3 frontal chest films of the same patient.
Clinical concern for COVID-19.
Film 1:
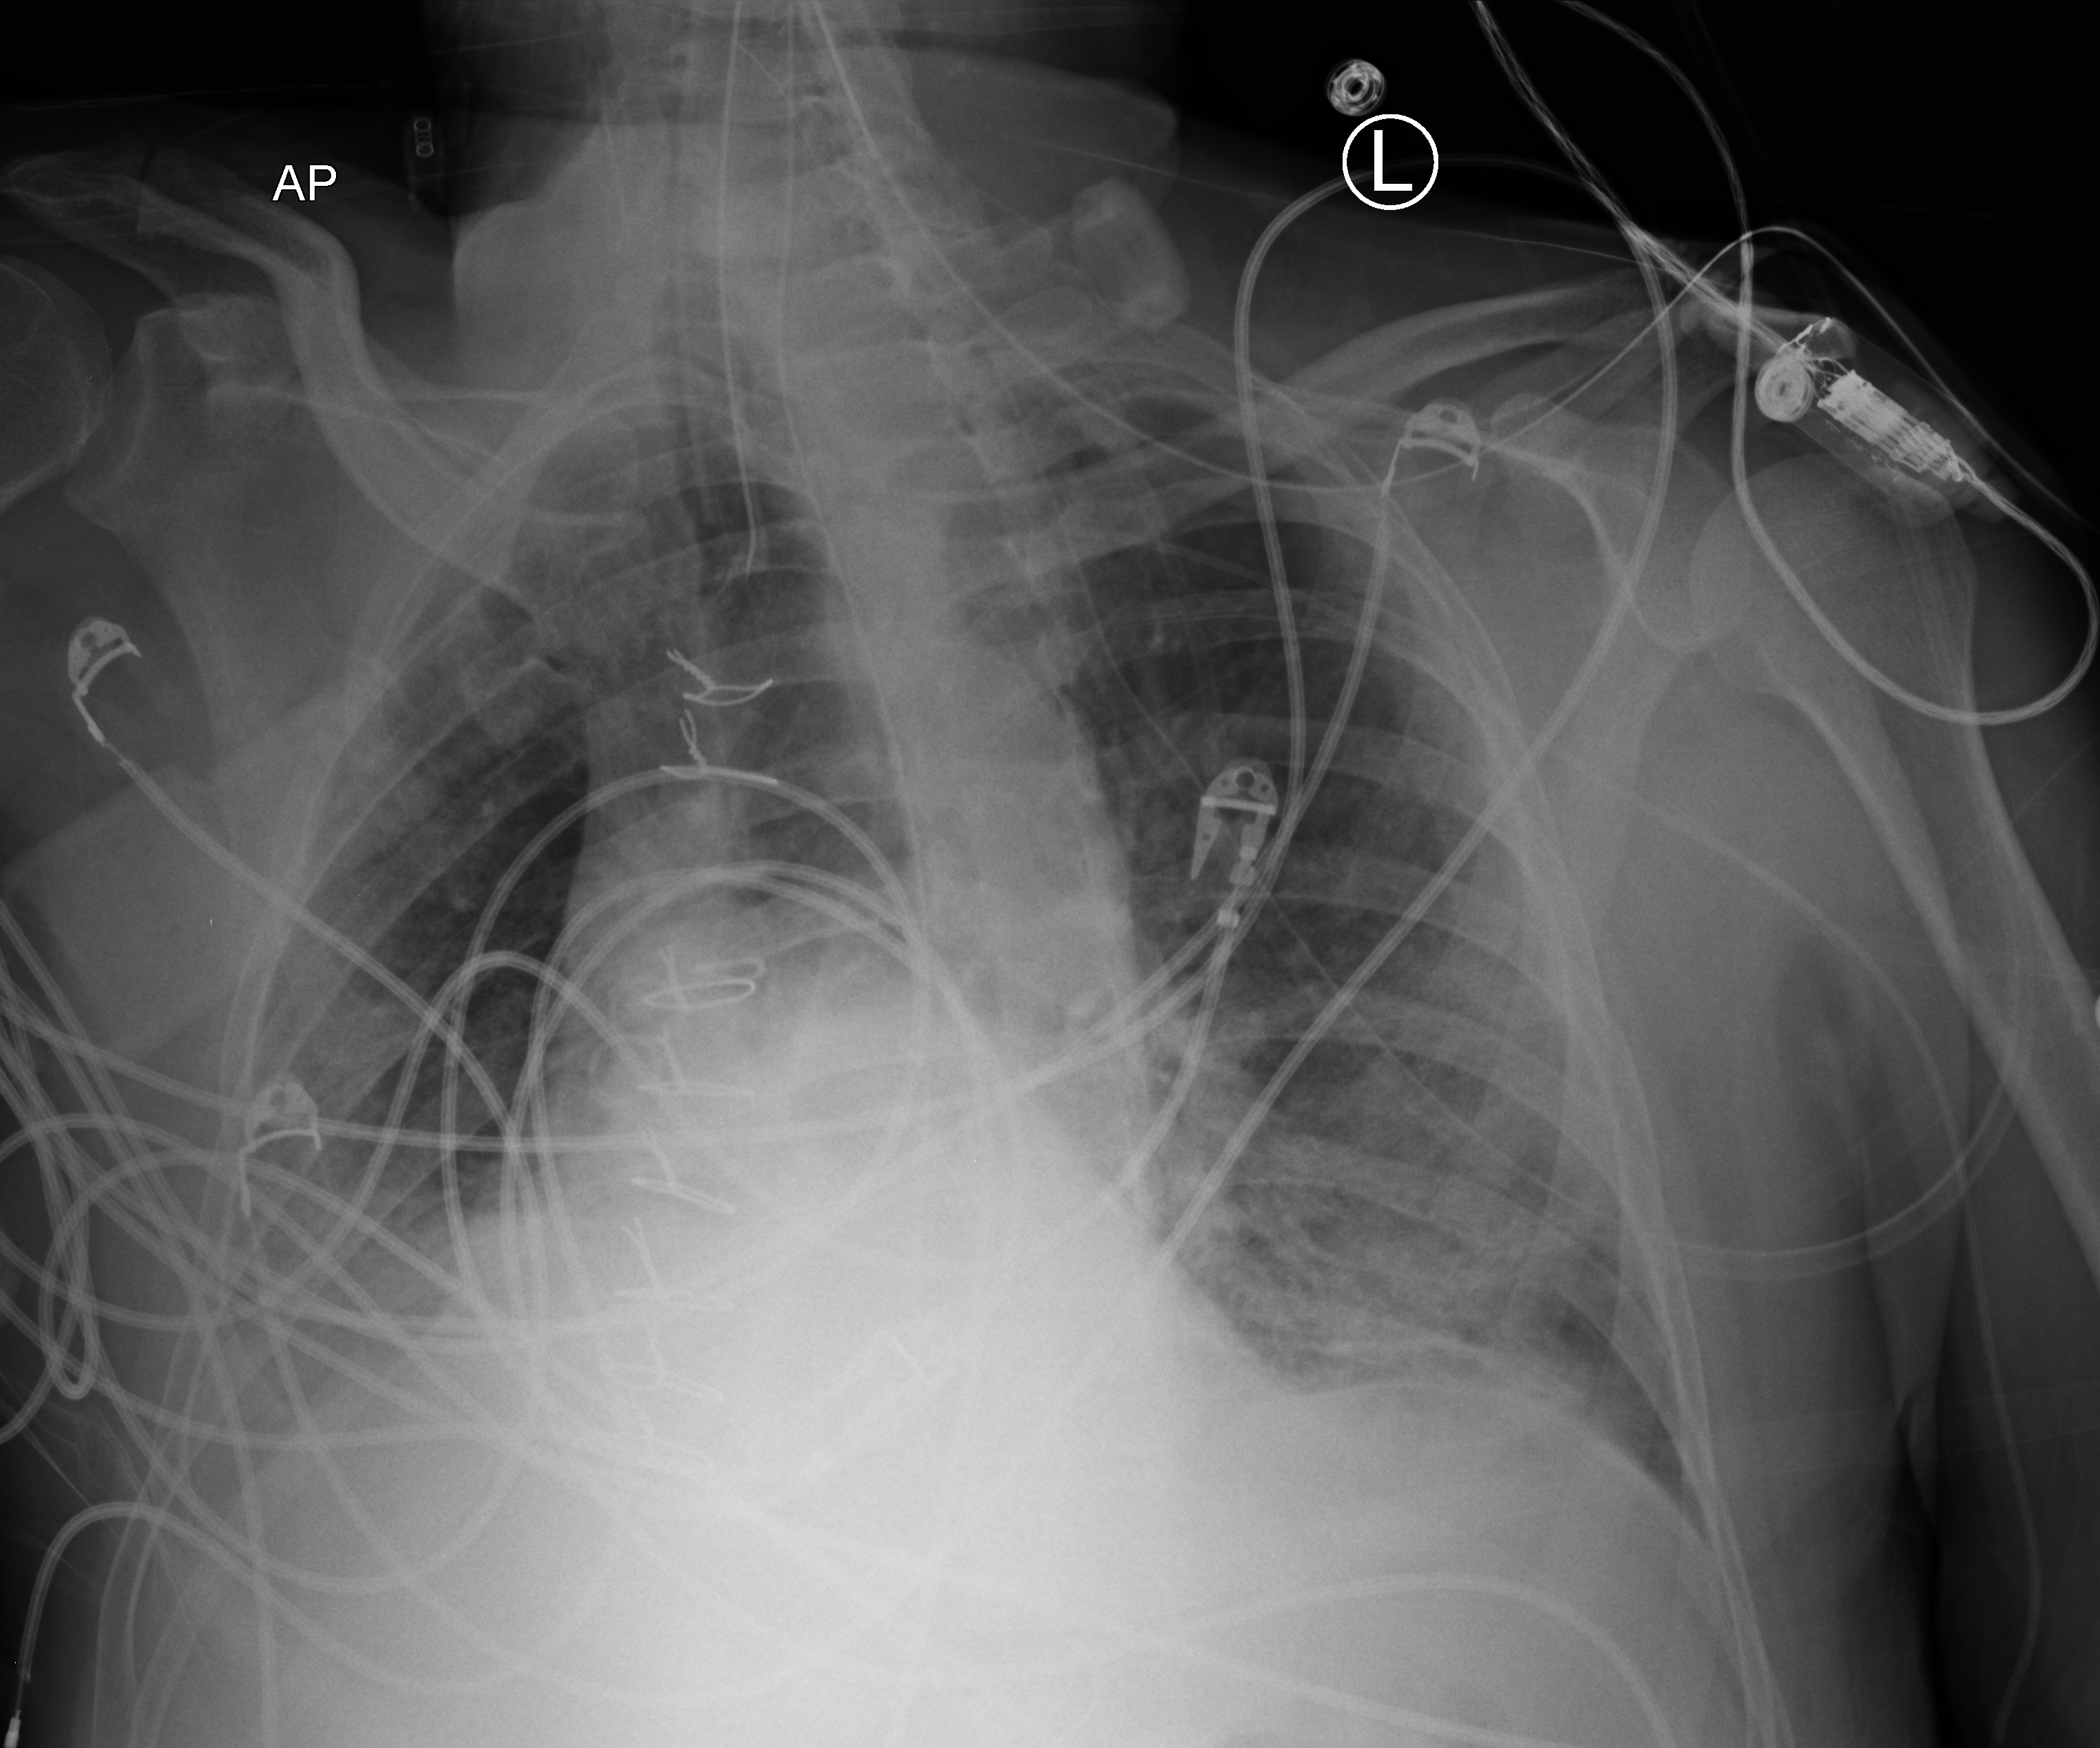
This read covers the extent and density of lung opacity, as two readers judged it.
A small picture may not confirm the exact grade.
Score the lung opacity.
Right lung: ground-glass opacity, involving 25–75% (readers differ). Left lung: one reader saw ground-glass opacity, involving 25–50%; the other saw mixed opacity, mostly ground-glass, involving 25–50%.
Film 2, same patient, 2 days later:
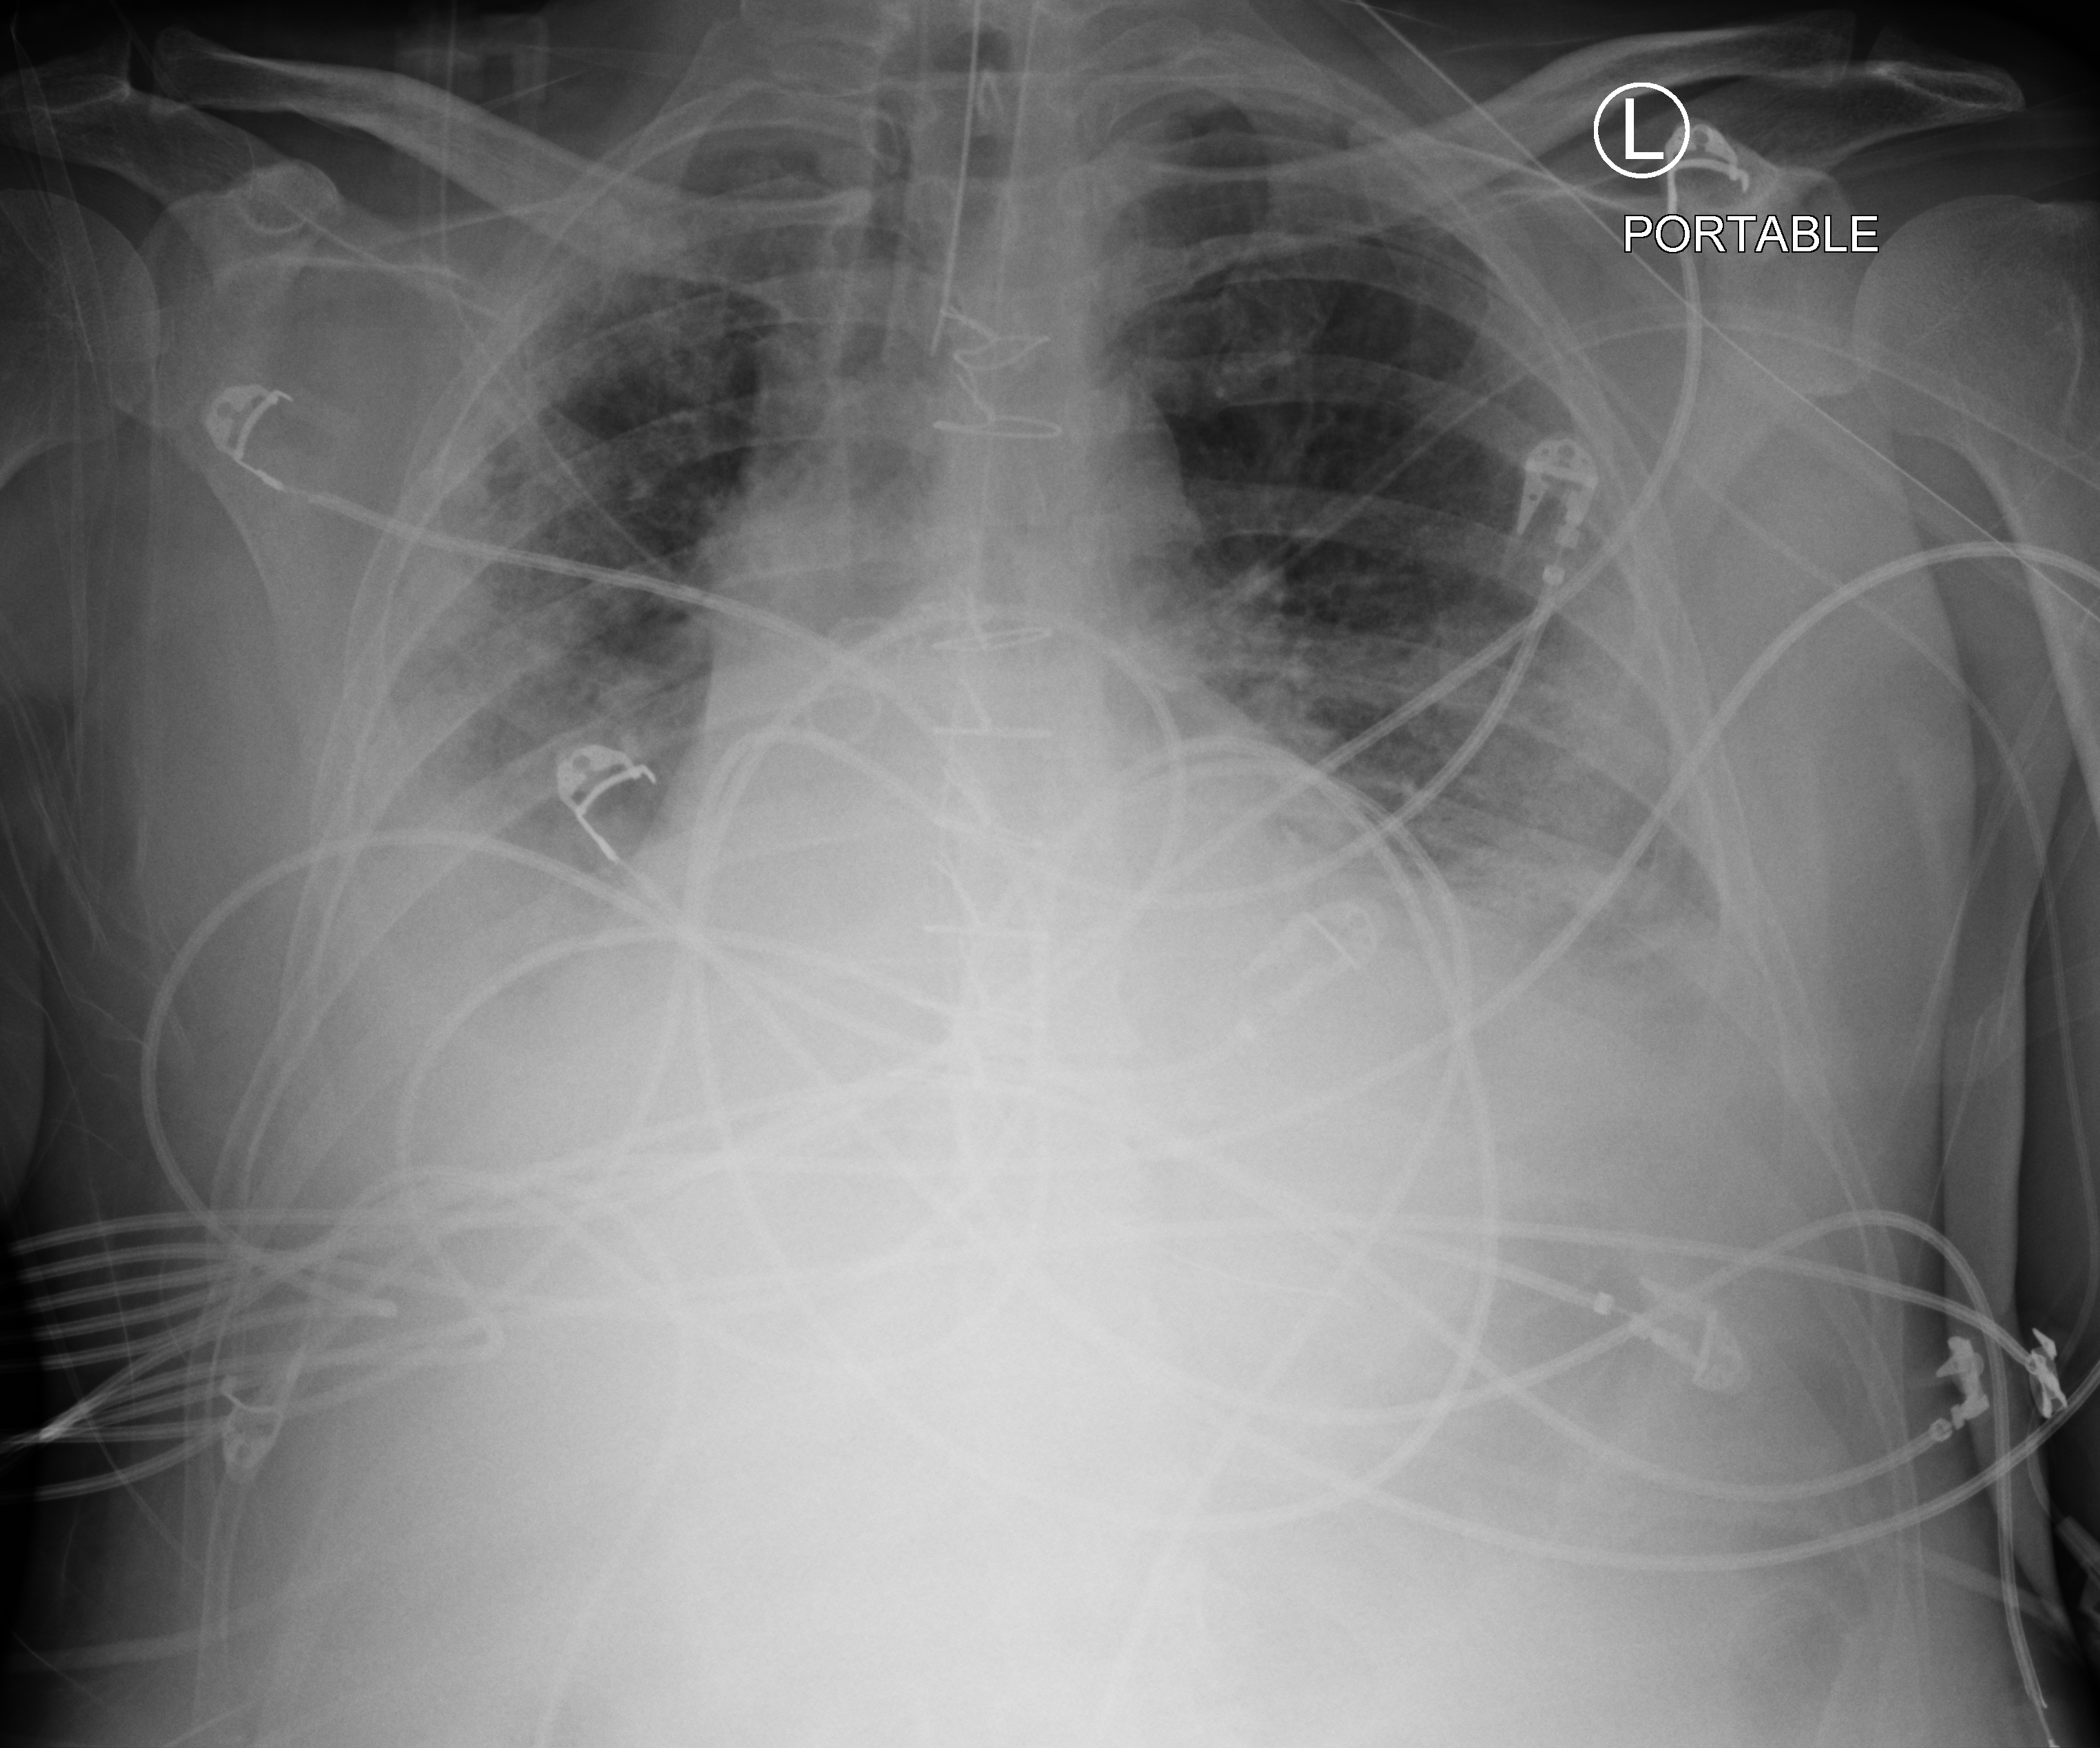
Right lung: one reader saw ground-glass opacity, involving 51–75%; the other saw mixed opacity, mostly ground-glass, involving 51–75%. Left lung: mixed opacity, mostly ground-glass, involving 25–50%.
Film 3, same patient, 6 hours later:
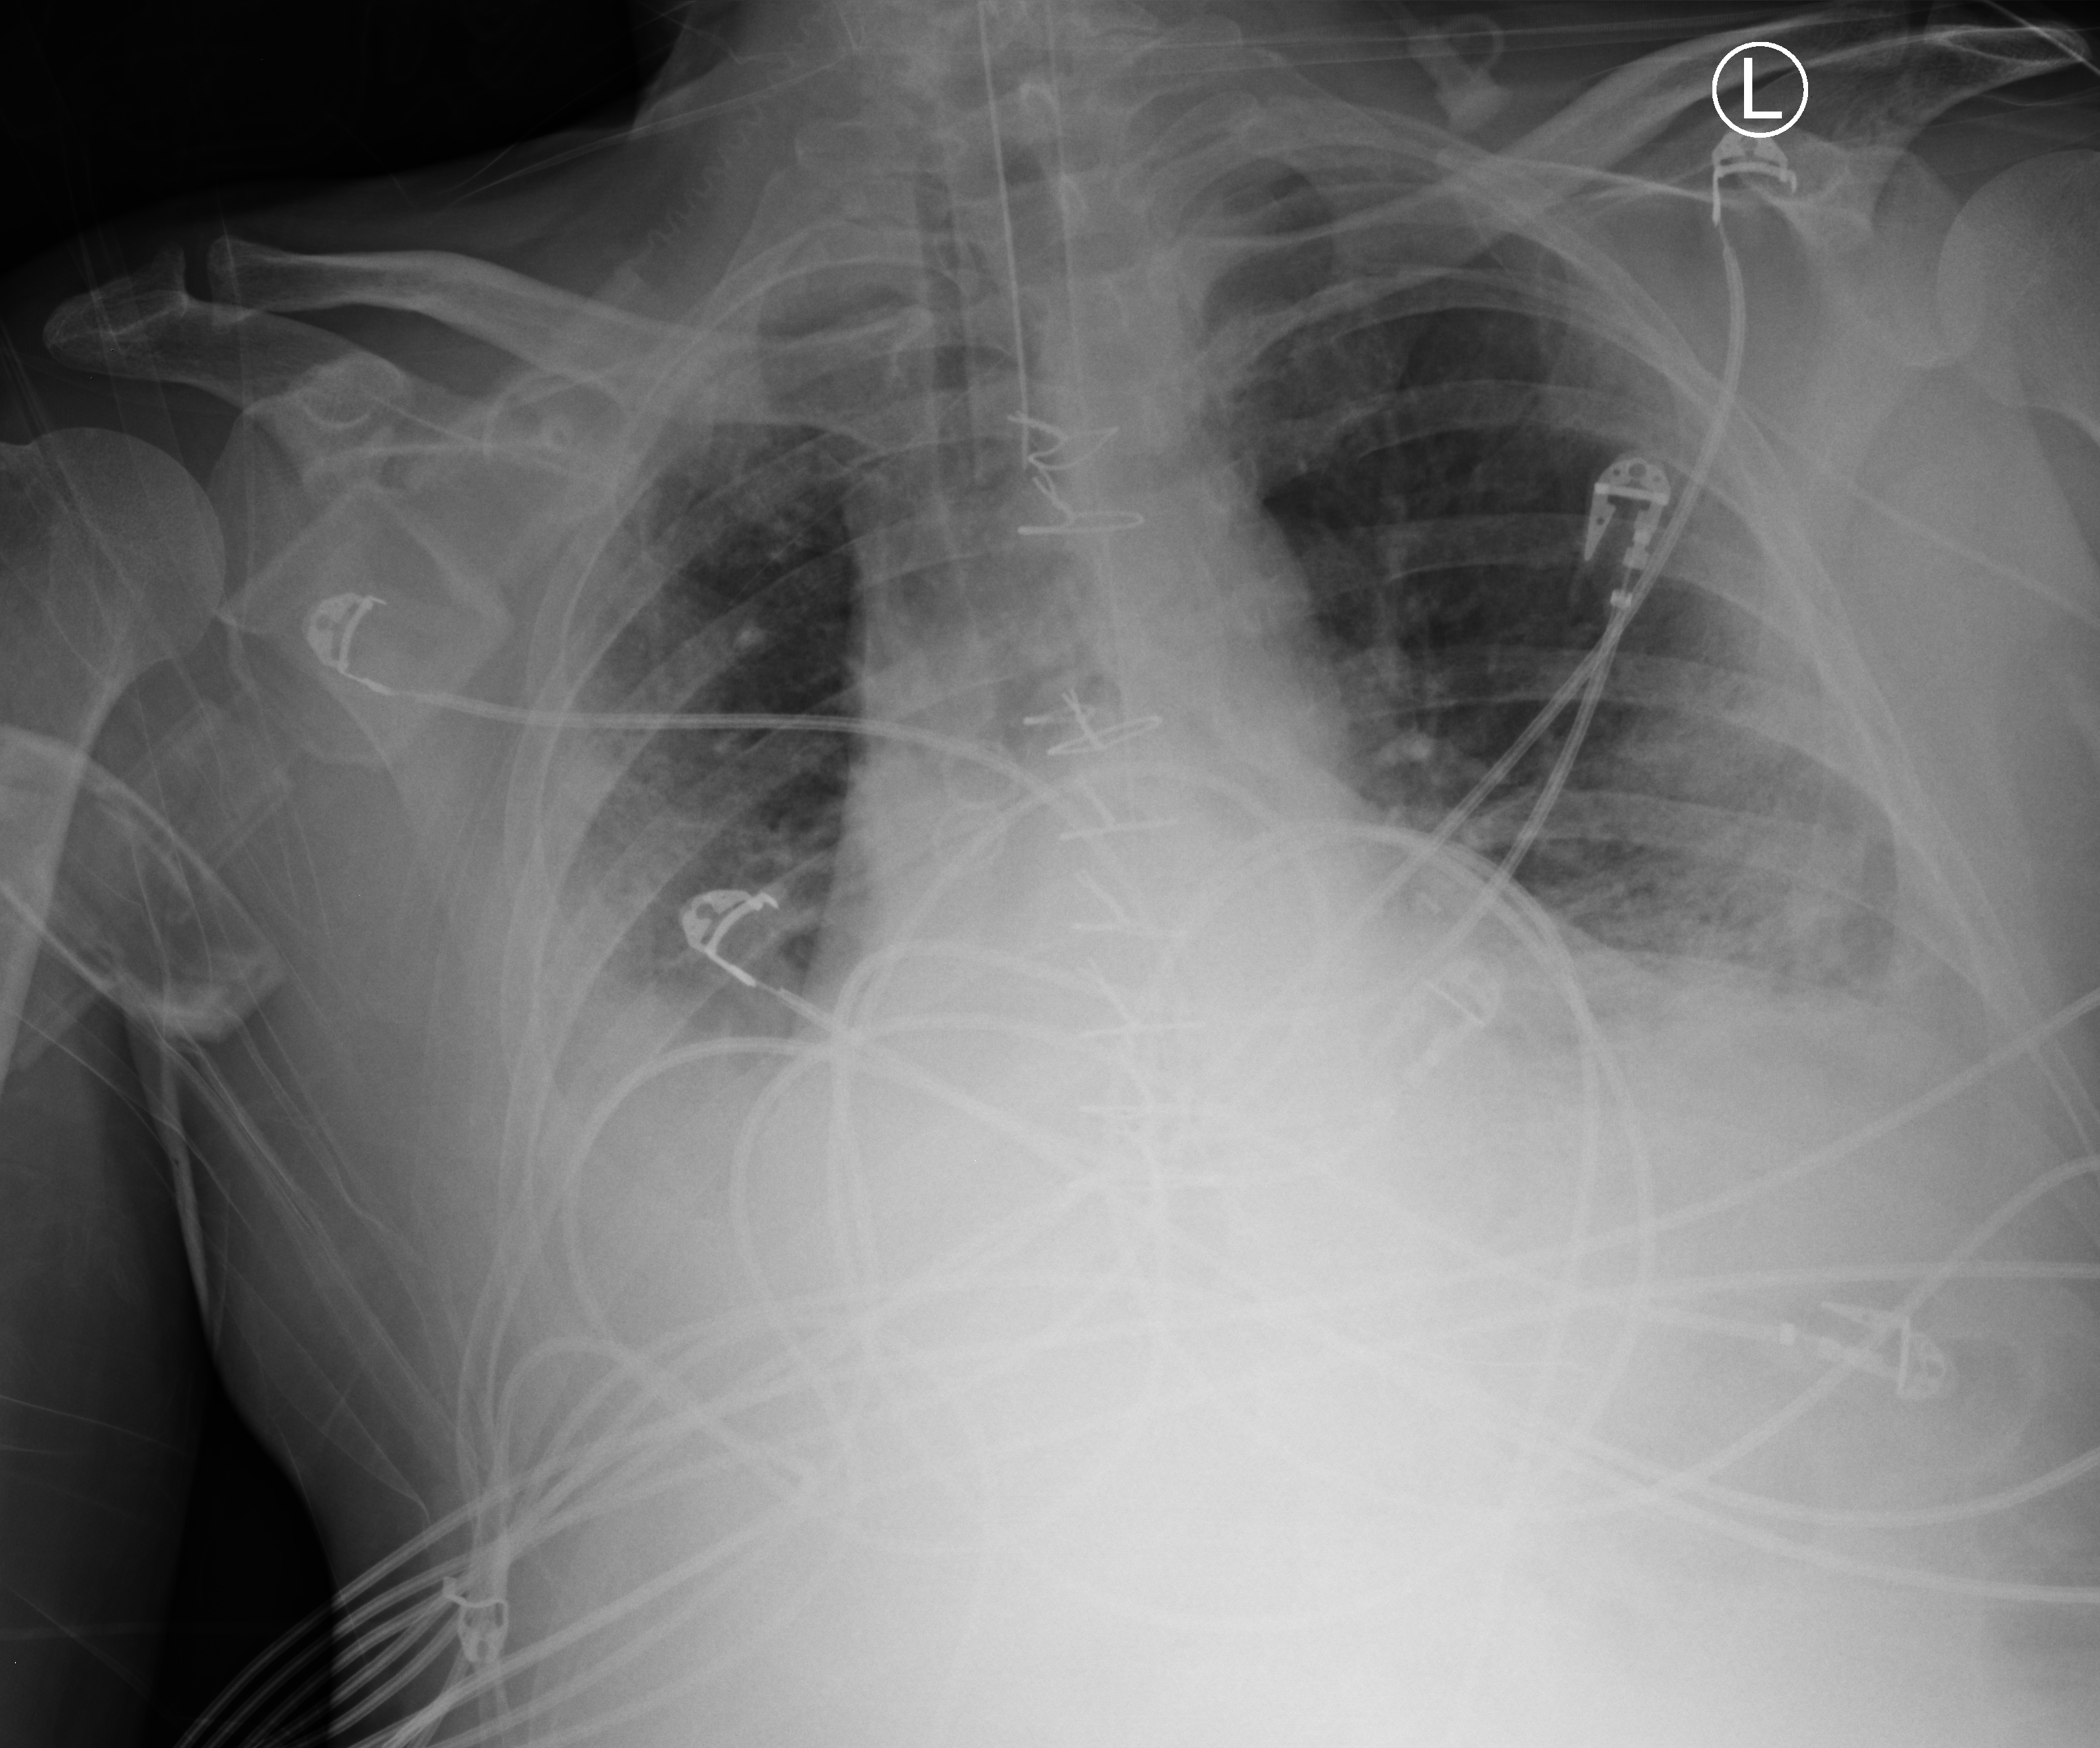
Right lung: one reader saw ground-glass opacity, involving 51–75%; the other saw mixed opacity, mostly ground-glass, involving 51–75%. Left lung: mixed opacity, mostly ground-glass, involving 25–50%.
Mean total extent rose from 4.5 of 8 on the first film to 5 on the last.